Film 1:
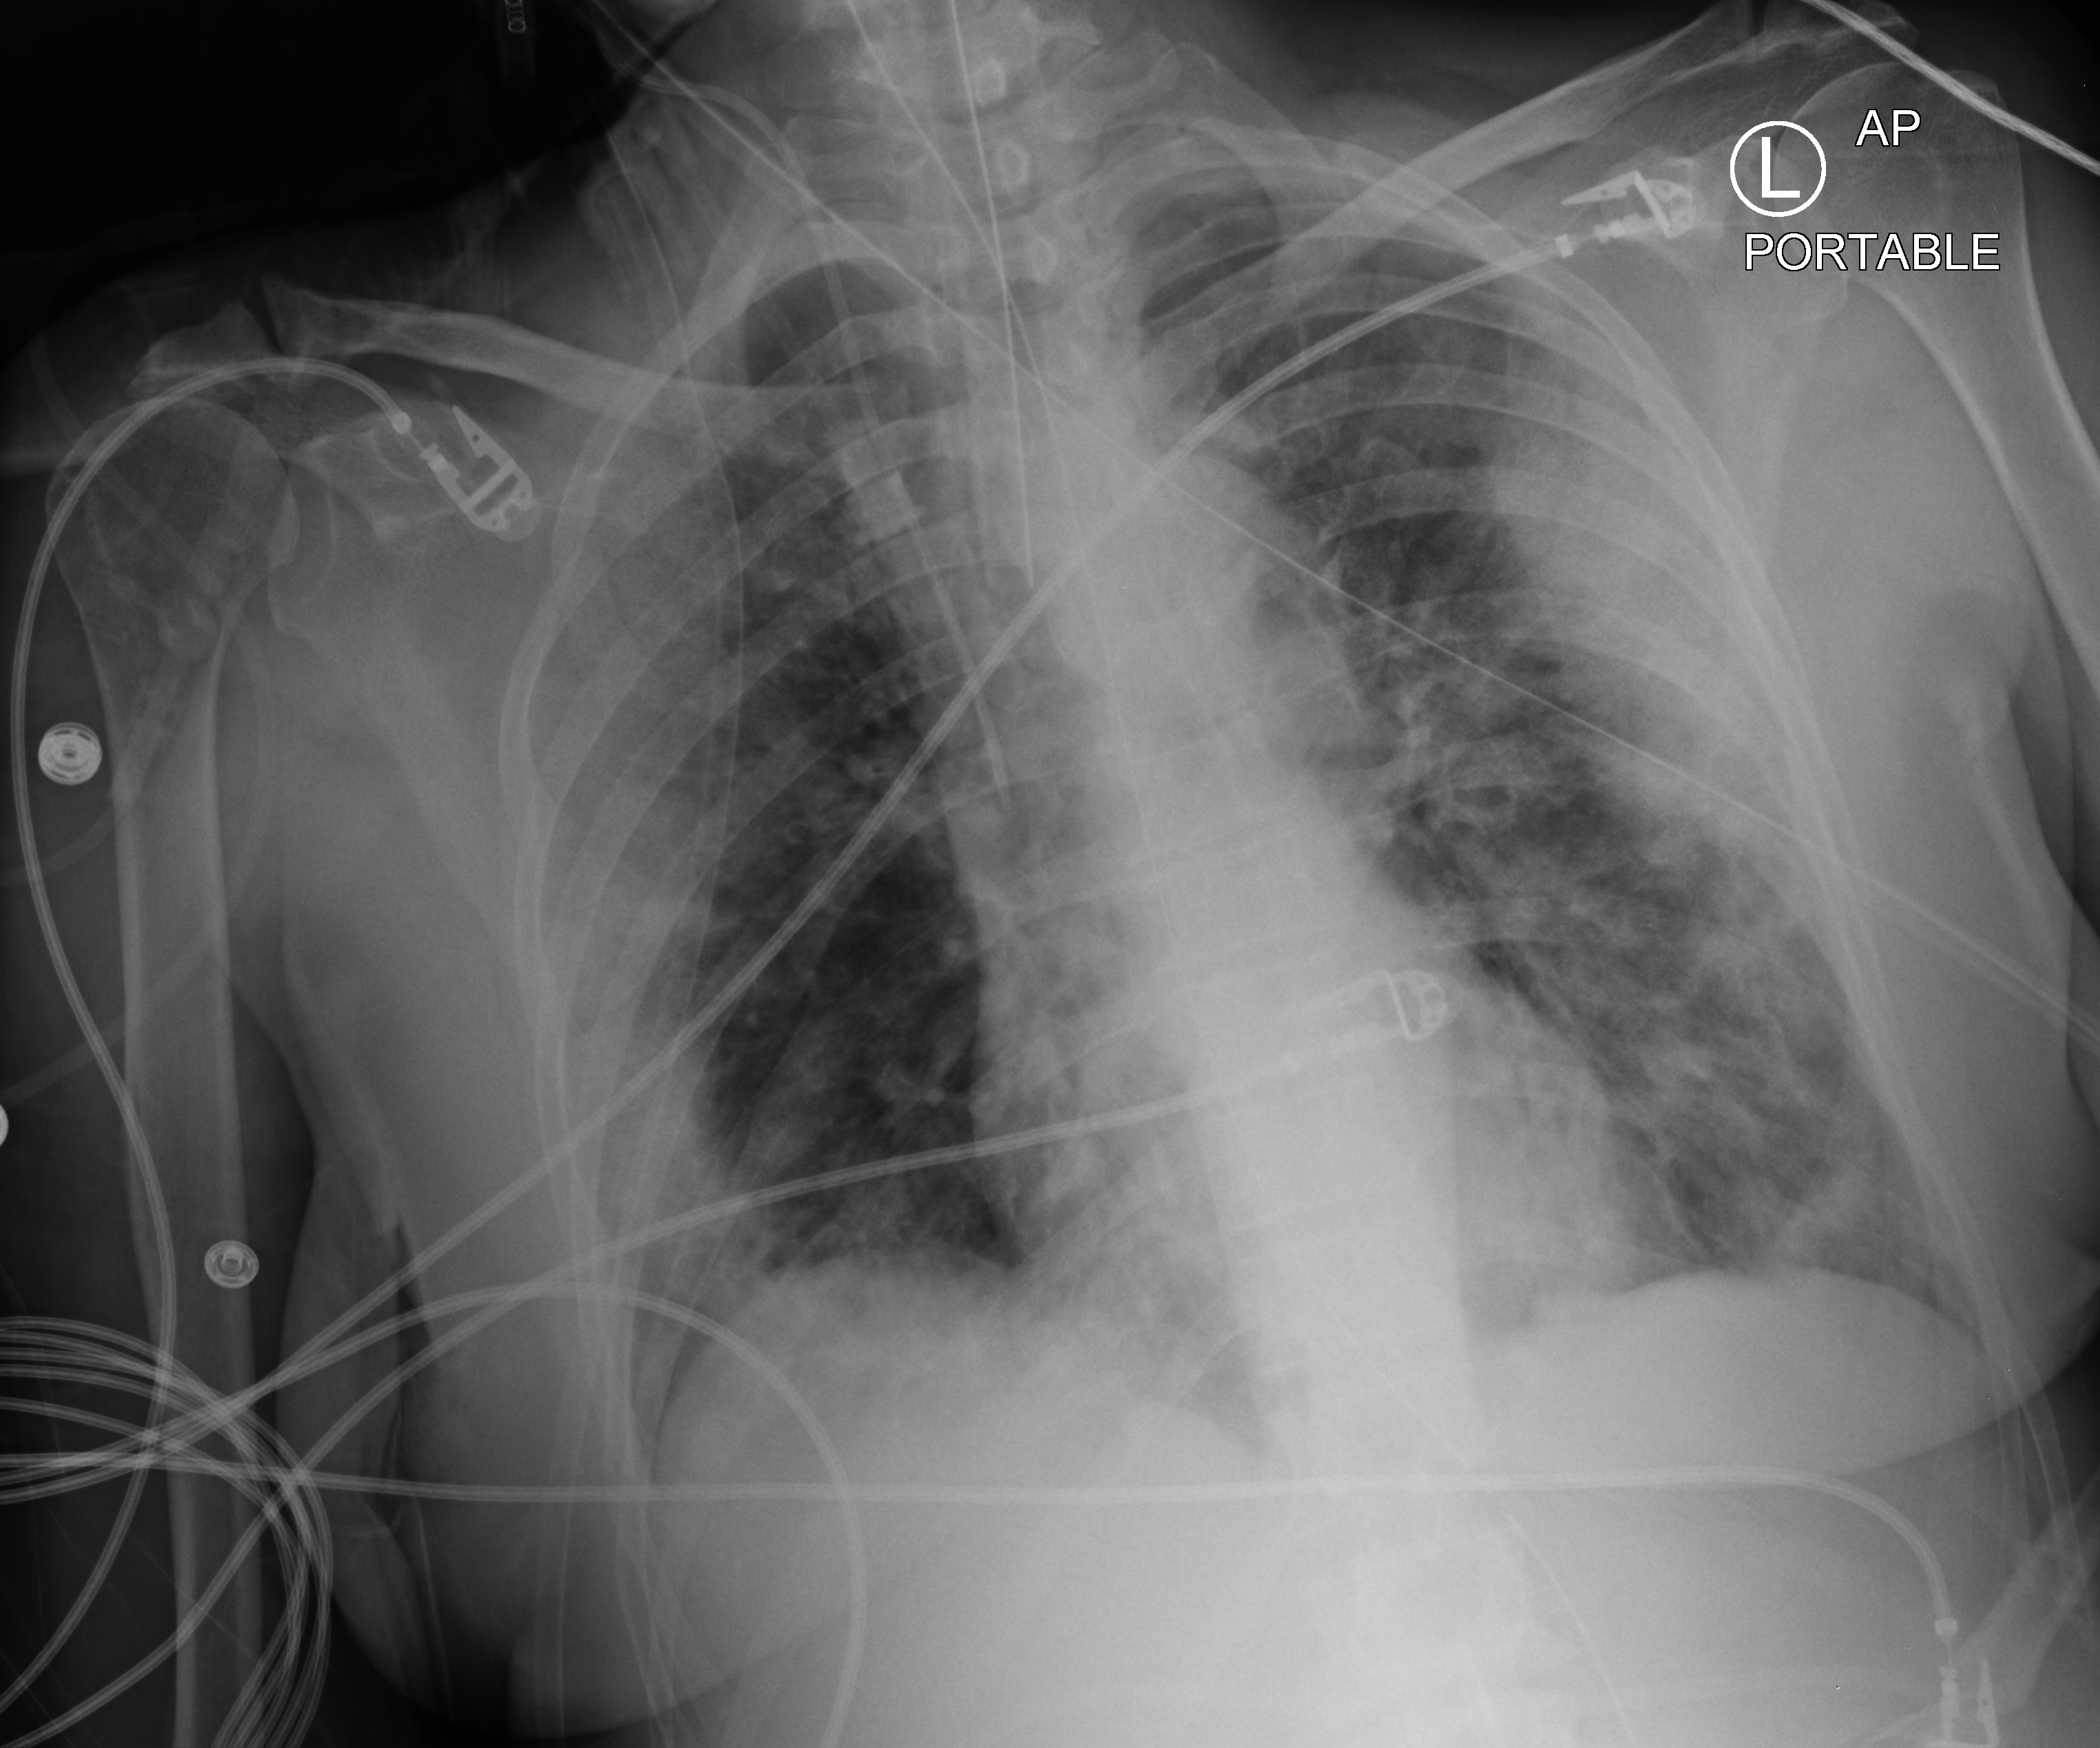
Frontal chest film.
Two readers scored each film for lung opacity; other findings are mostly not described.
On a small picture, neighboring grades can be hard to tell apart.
Right lung: mixed opacity, mostly ground-glass, involving 51–100% (readers differ). Left lung: mixed opacity, mostly ground-glass, involving 51–75%.
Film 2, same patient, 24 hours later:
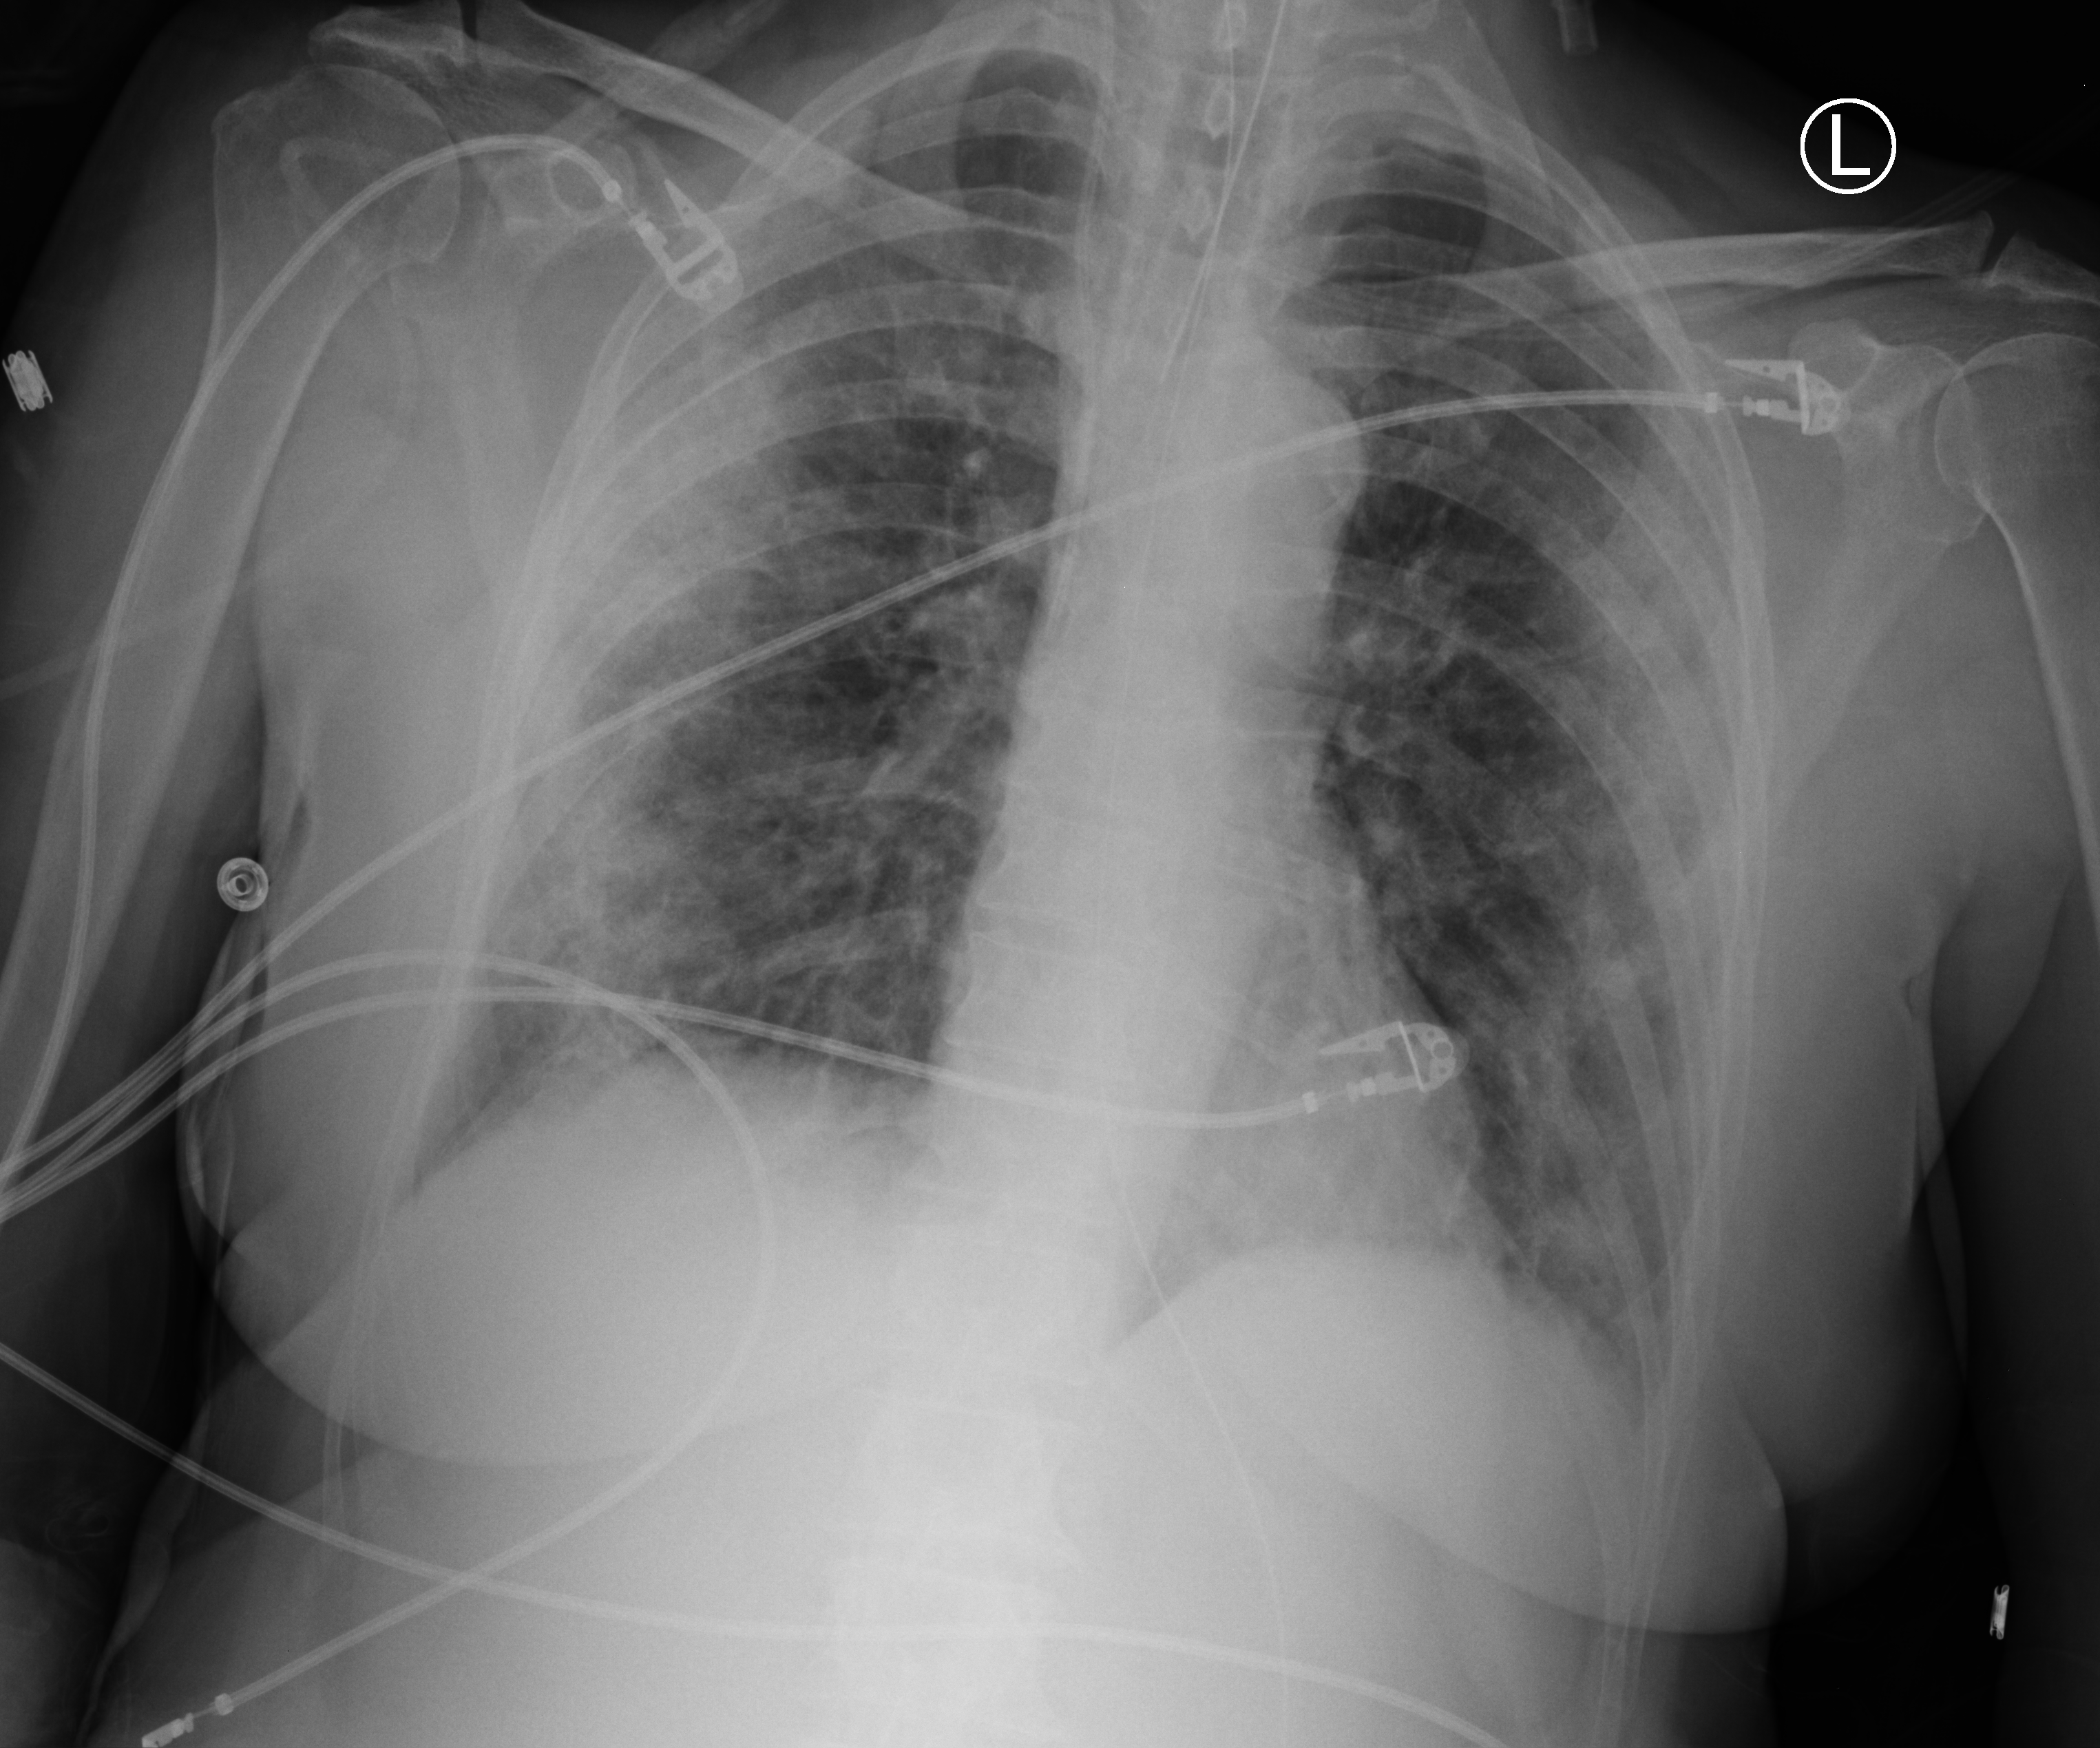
Right lung: one reader saw mixed opacity, mostly ground-glass, involving 51–75%; the other saw ground-glass opacity, involving 51–75%. Left lung: one reader saw mixed opacity, mostly ground-glass, involving 51–75%; the other saw ground-glass opacity, involving 25–50%.
Mean total extent fell from 6.5 of 8 on the first film to 5.5 on the last.